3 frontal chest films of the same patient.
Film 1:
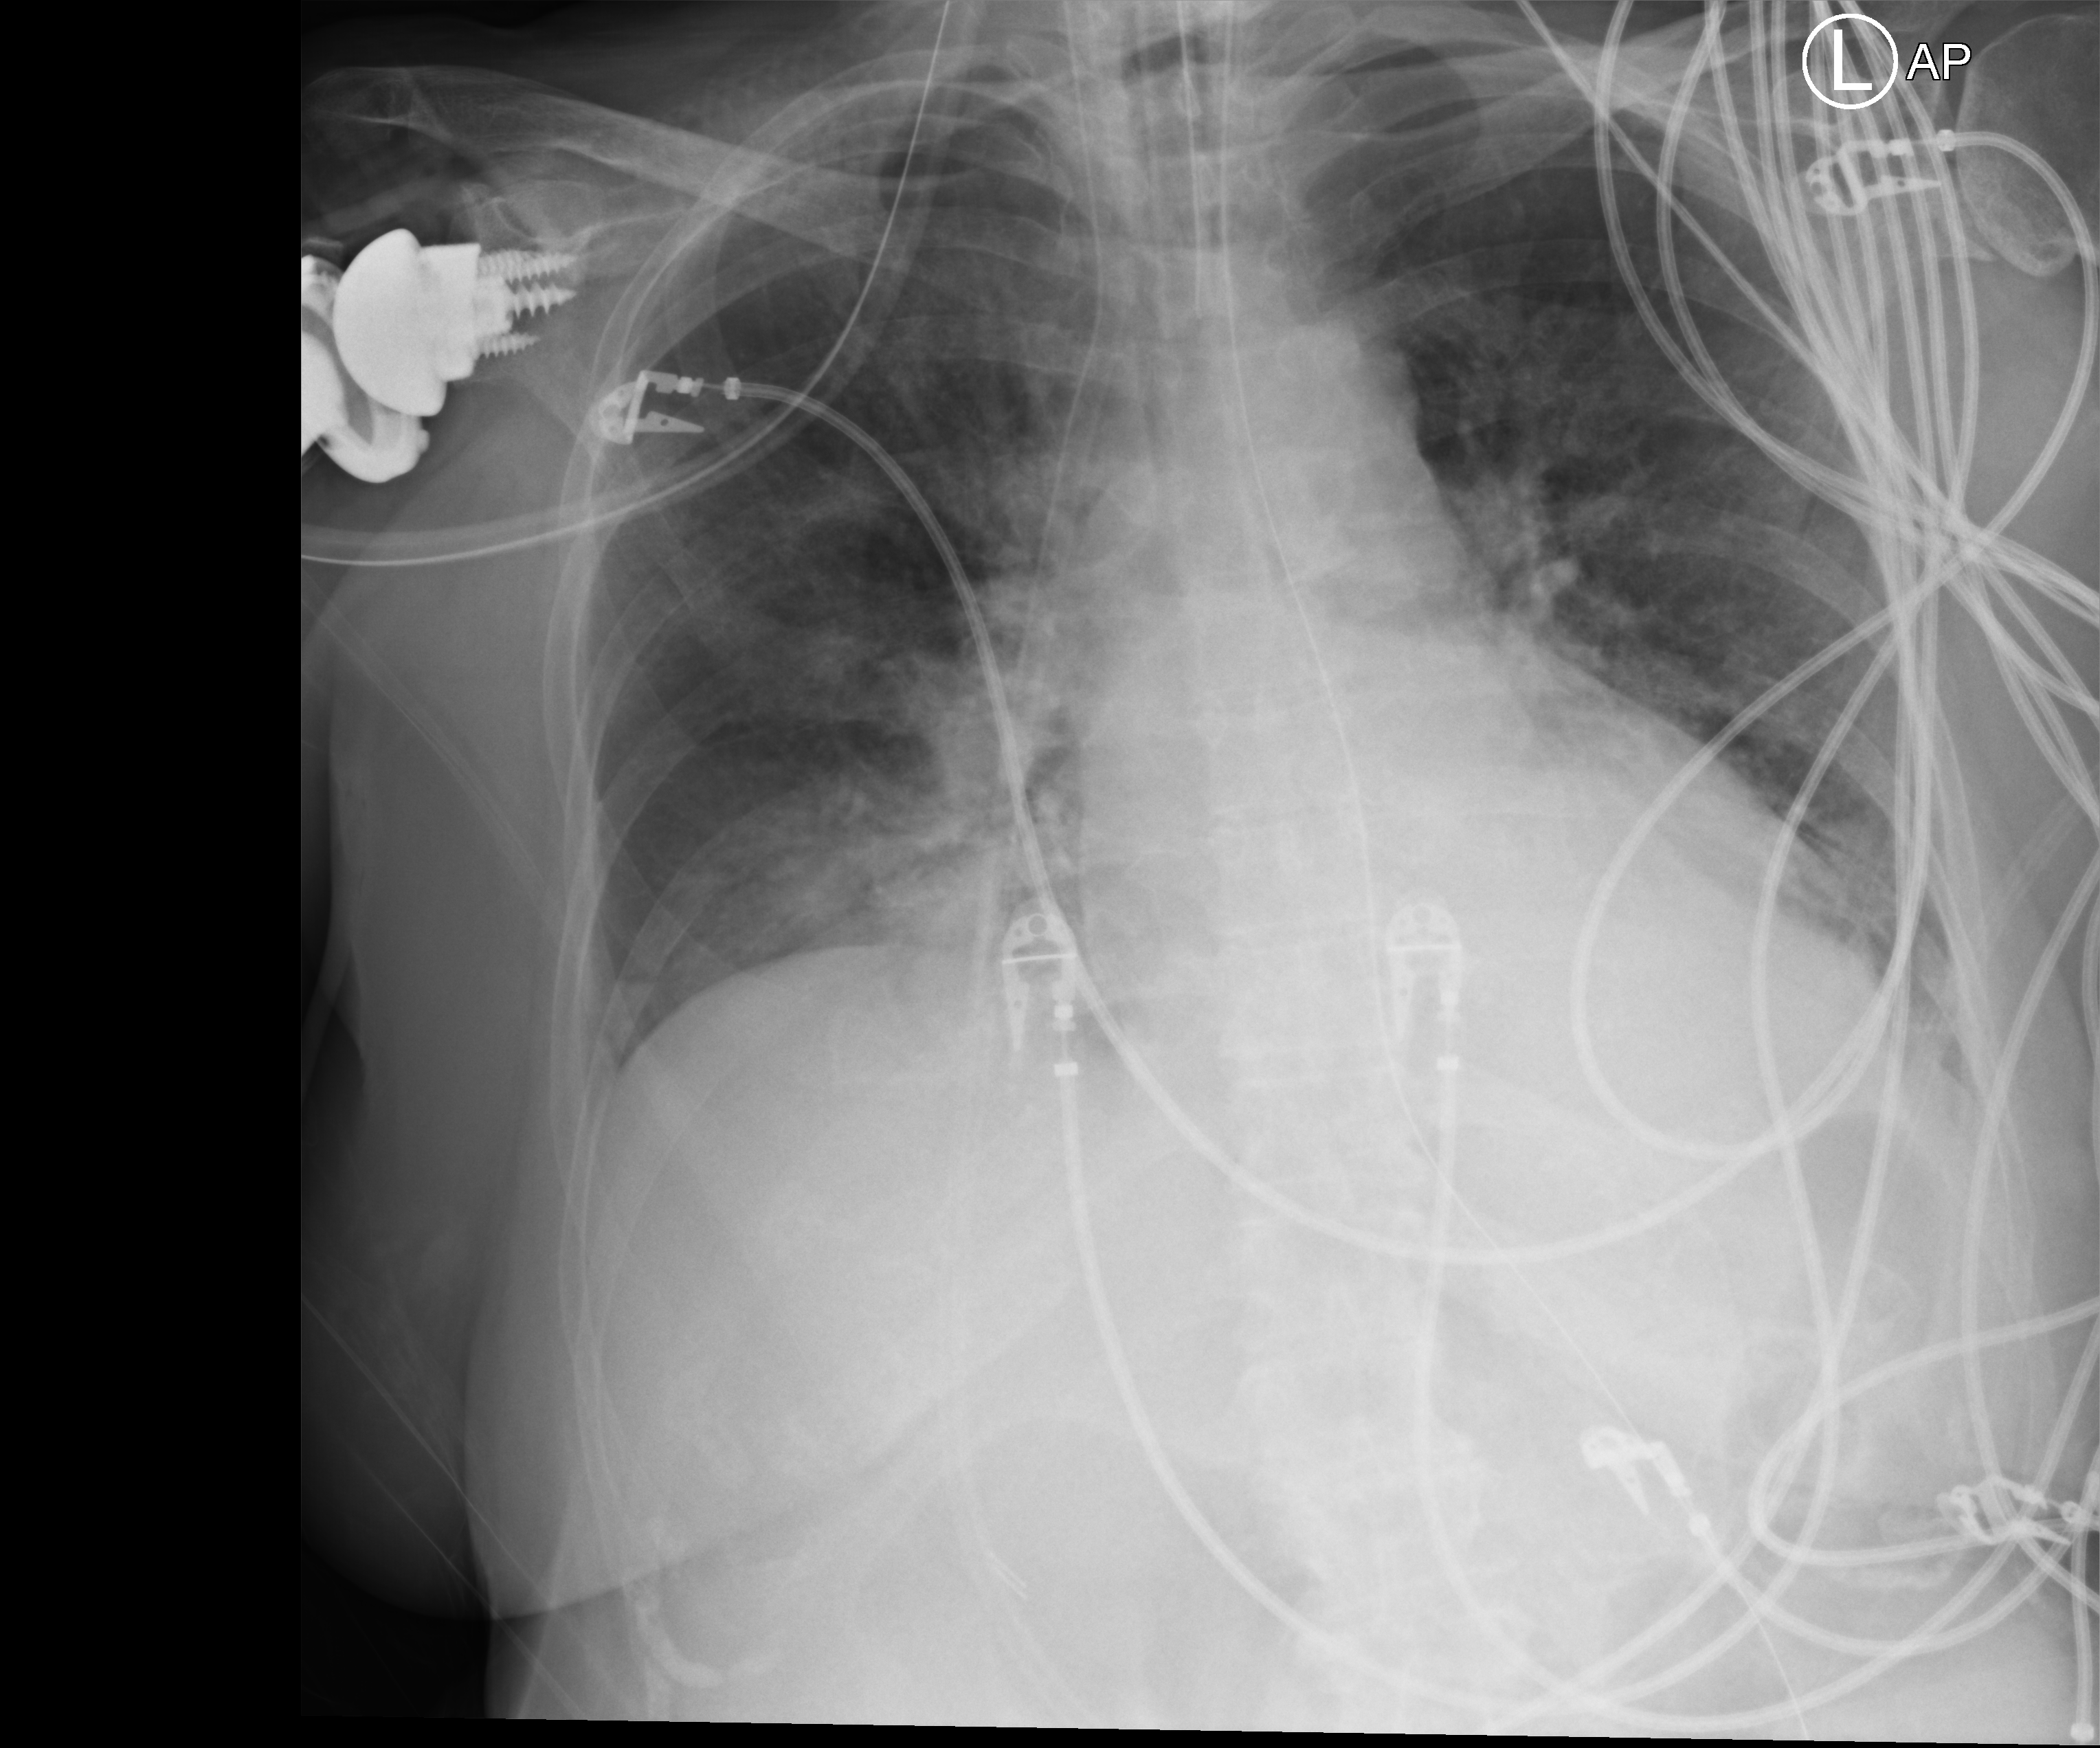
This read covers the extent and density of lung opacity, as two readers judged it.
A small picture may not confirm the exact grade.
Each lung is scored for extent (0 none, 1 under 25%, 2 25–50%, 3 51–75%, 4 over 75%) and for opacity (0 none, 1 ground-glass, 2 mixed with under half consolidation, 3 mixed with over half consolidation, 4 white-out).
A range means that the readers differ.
Right lung extent 1–2, opacity 2; left lung extent 1–2, opacity 2. Mean totals: extent 3 of 8, opacity 4 of 8.
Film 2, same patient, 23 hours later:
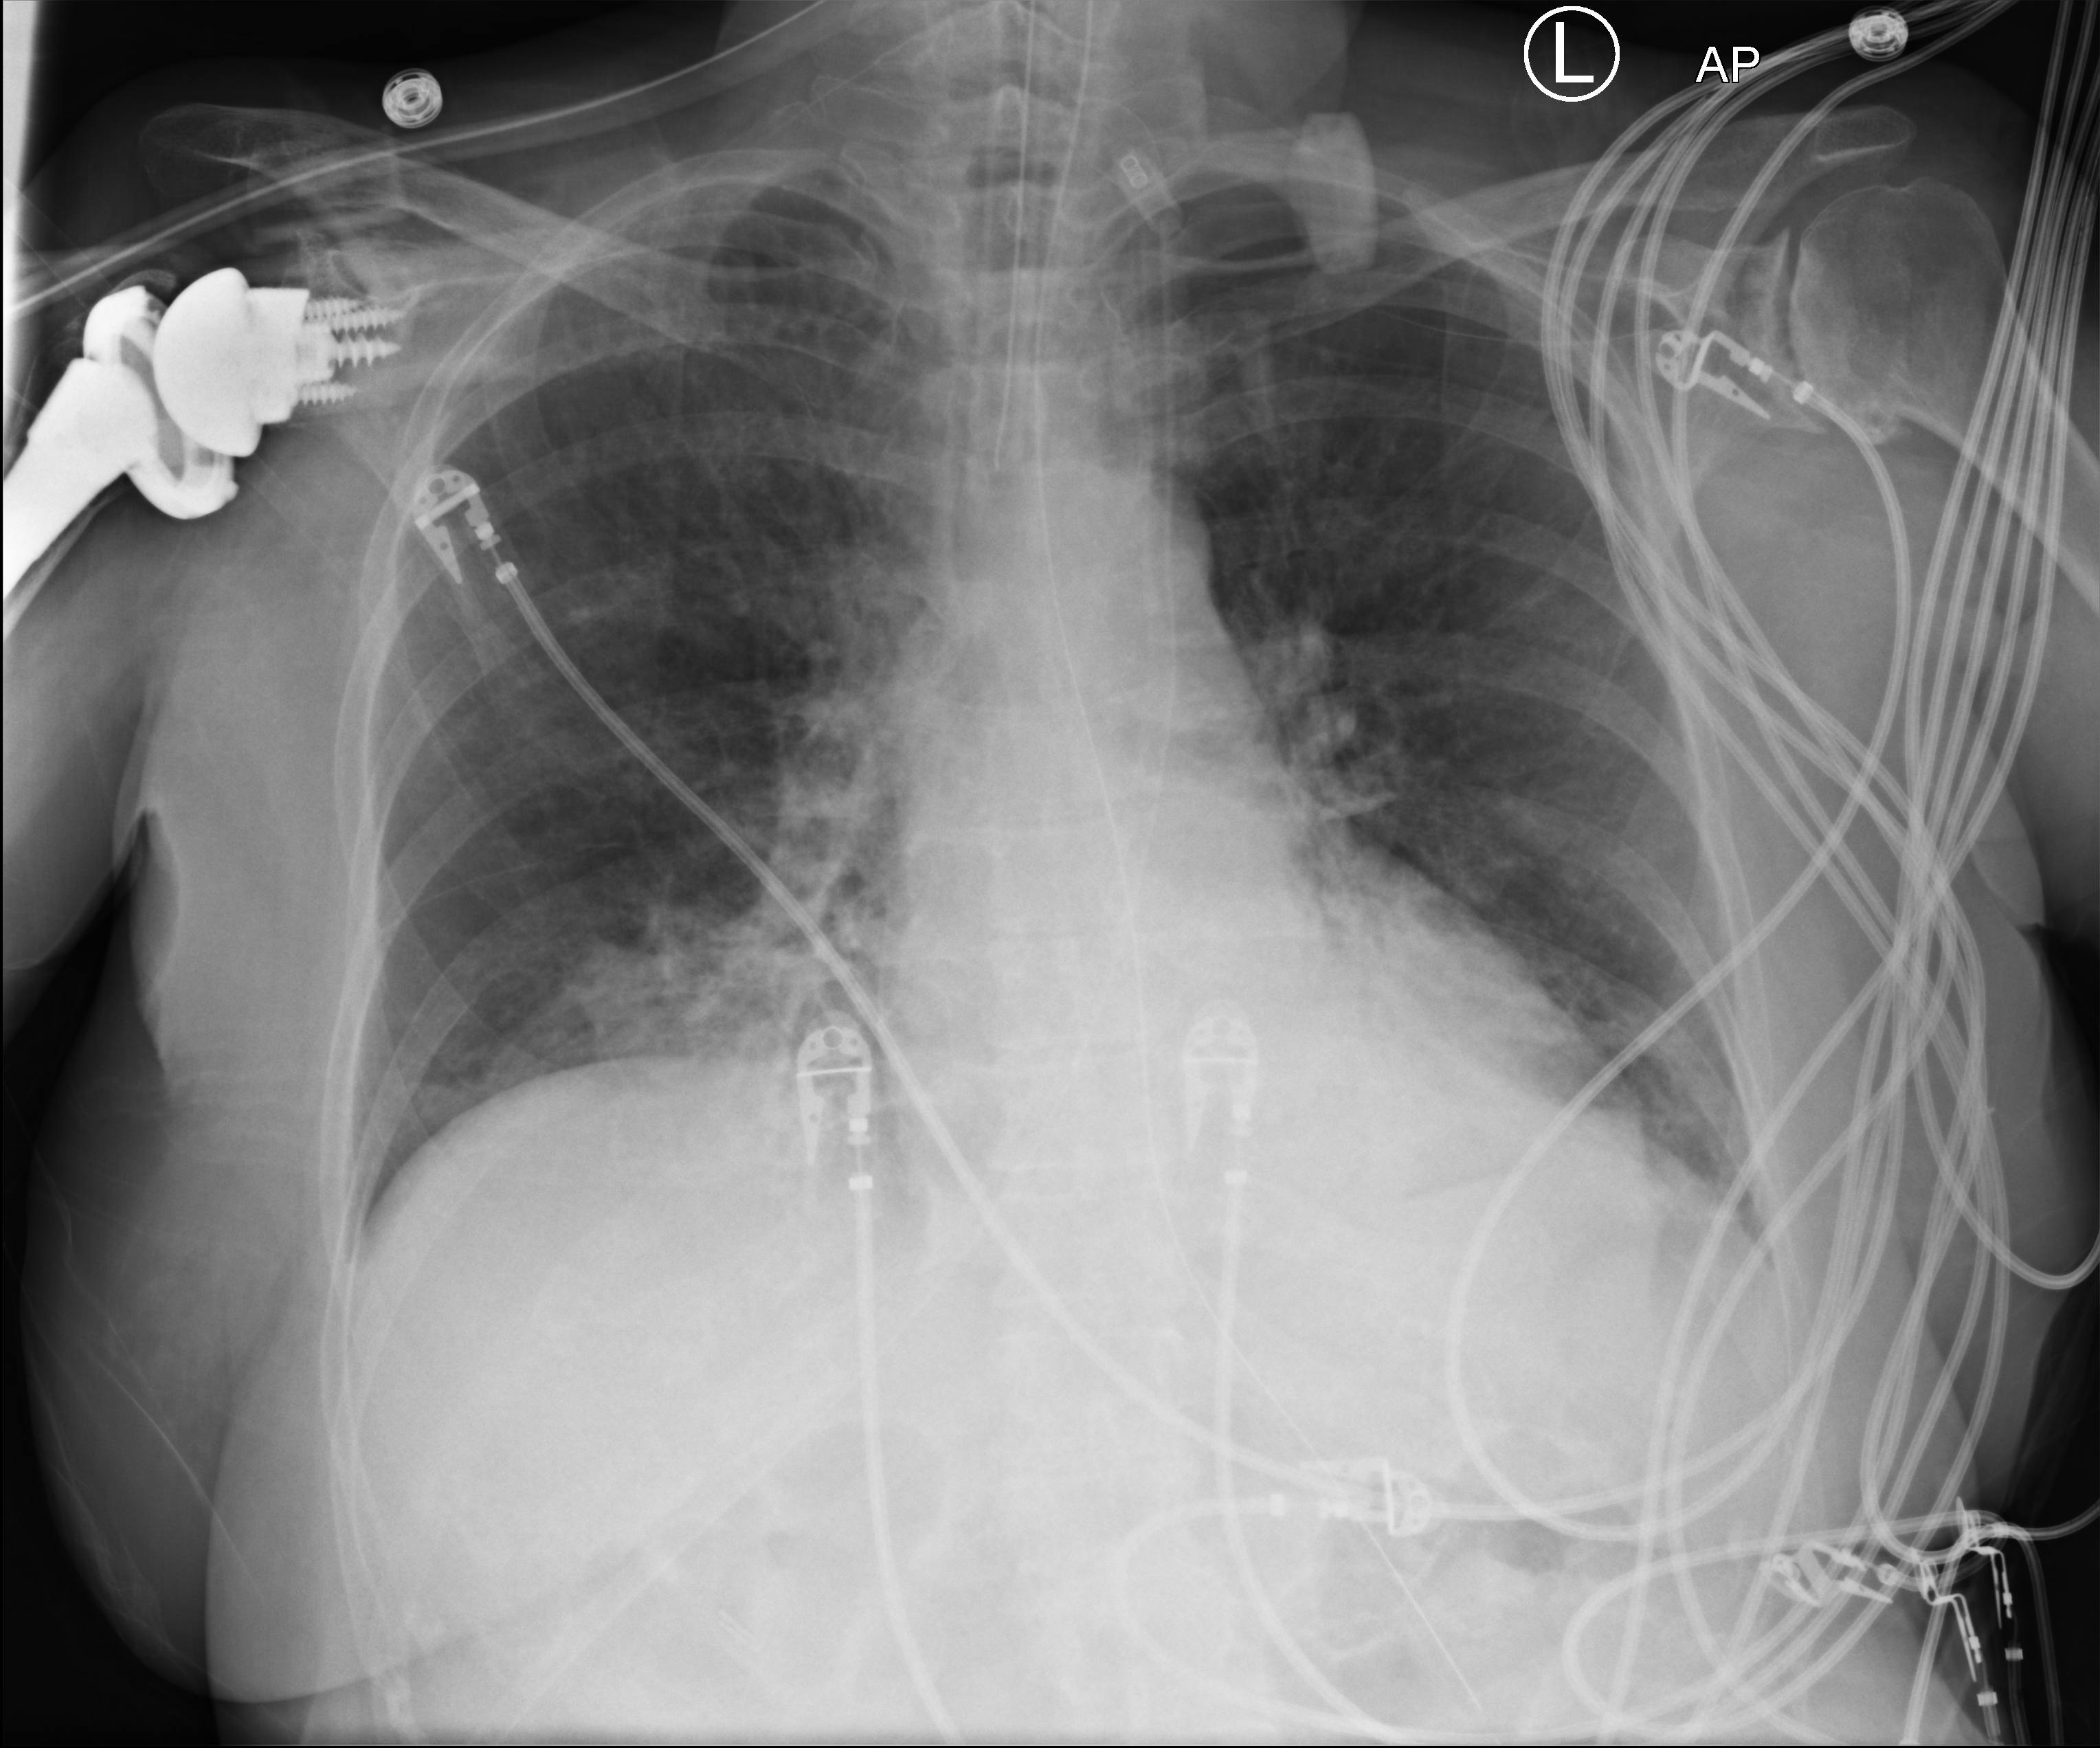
Right lung extent 1–2, opacity 2; left lung extent 1–2, opacity 2. Mean totals: extent 3 of 8, opacity 4 of 8.
Note: bibasilar airspace disease.
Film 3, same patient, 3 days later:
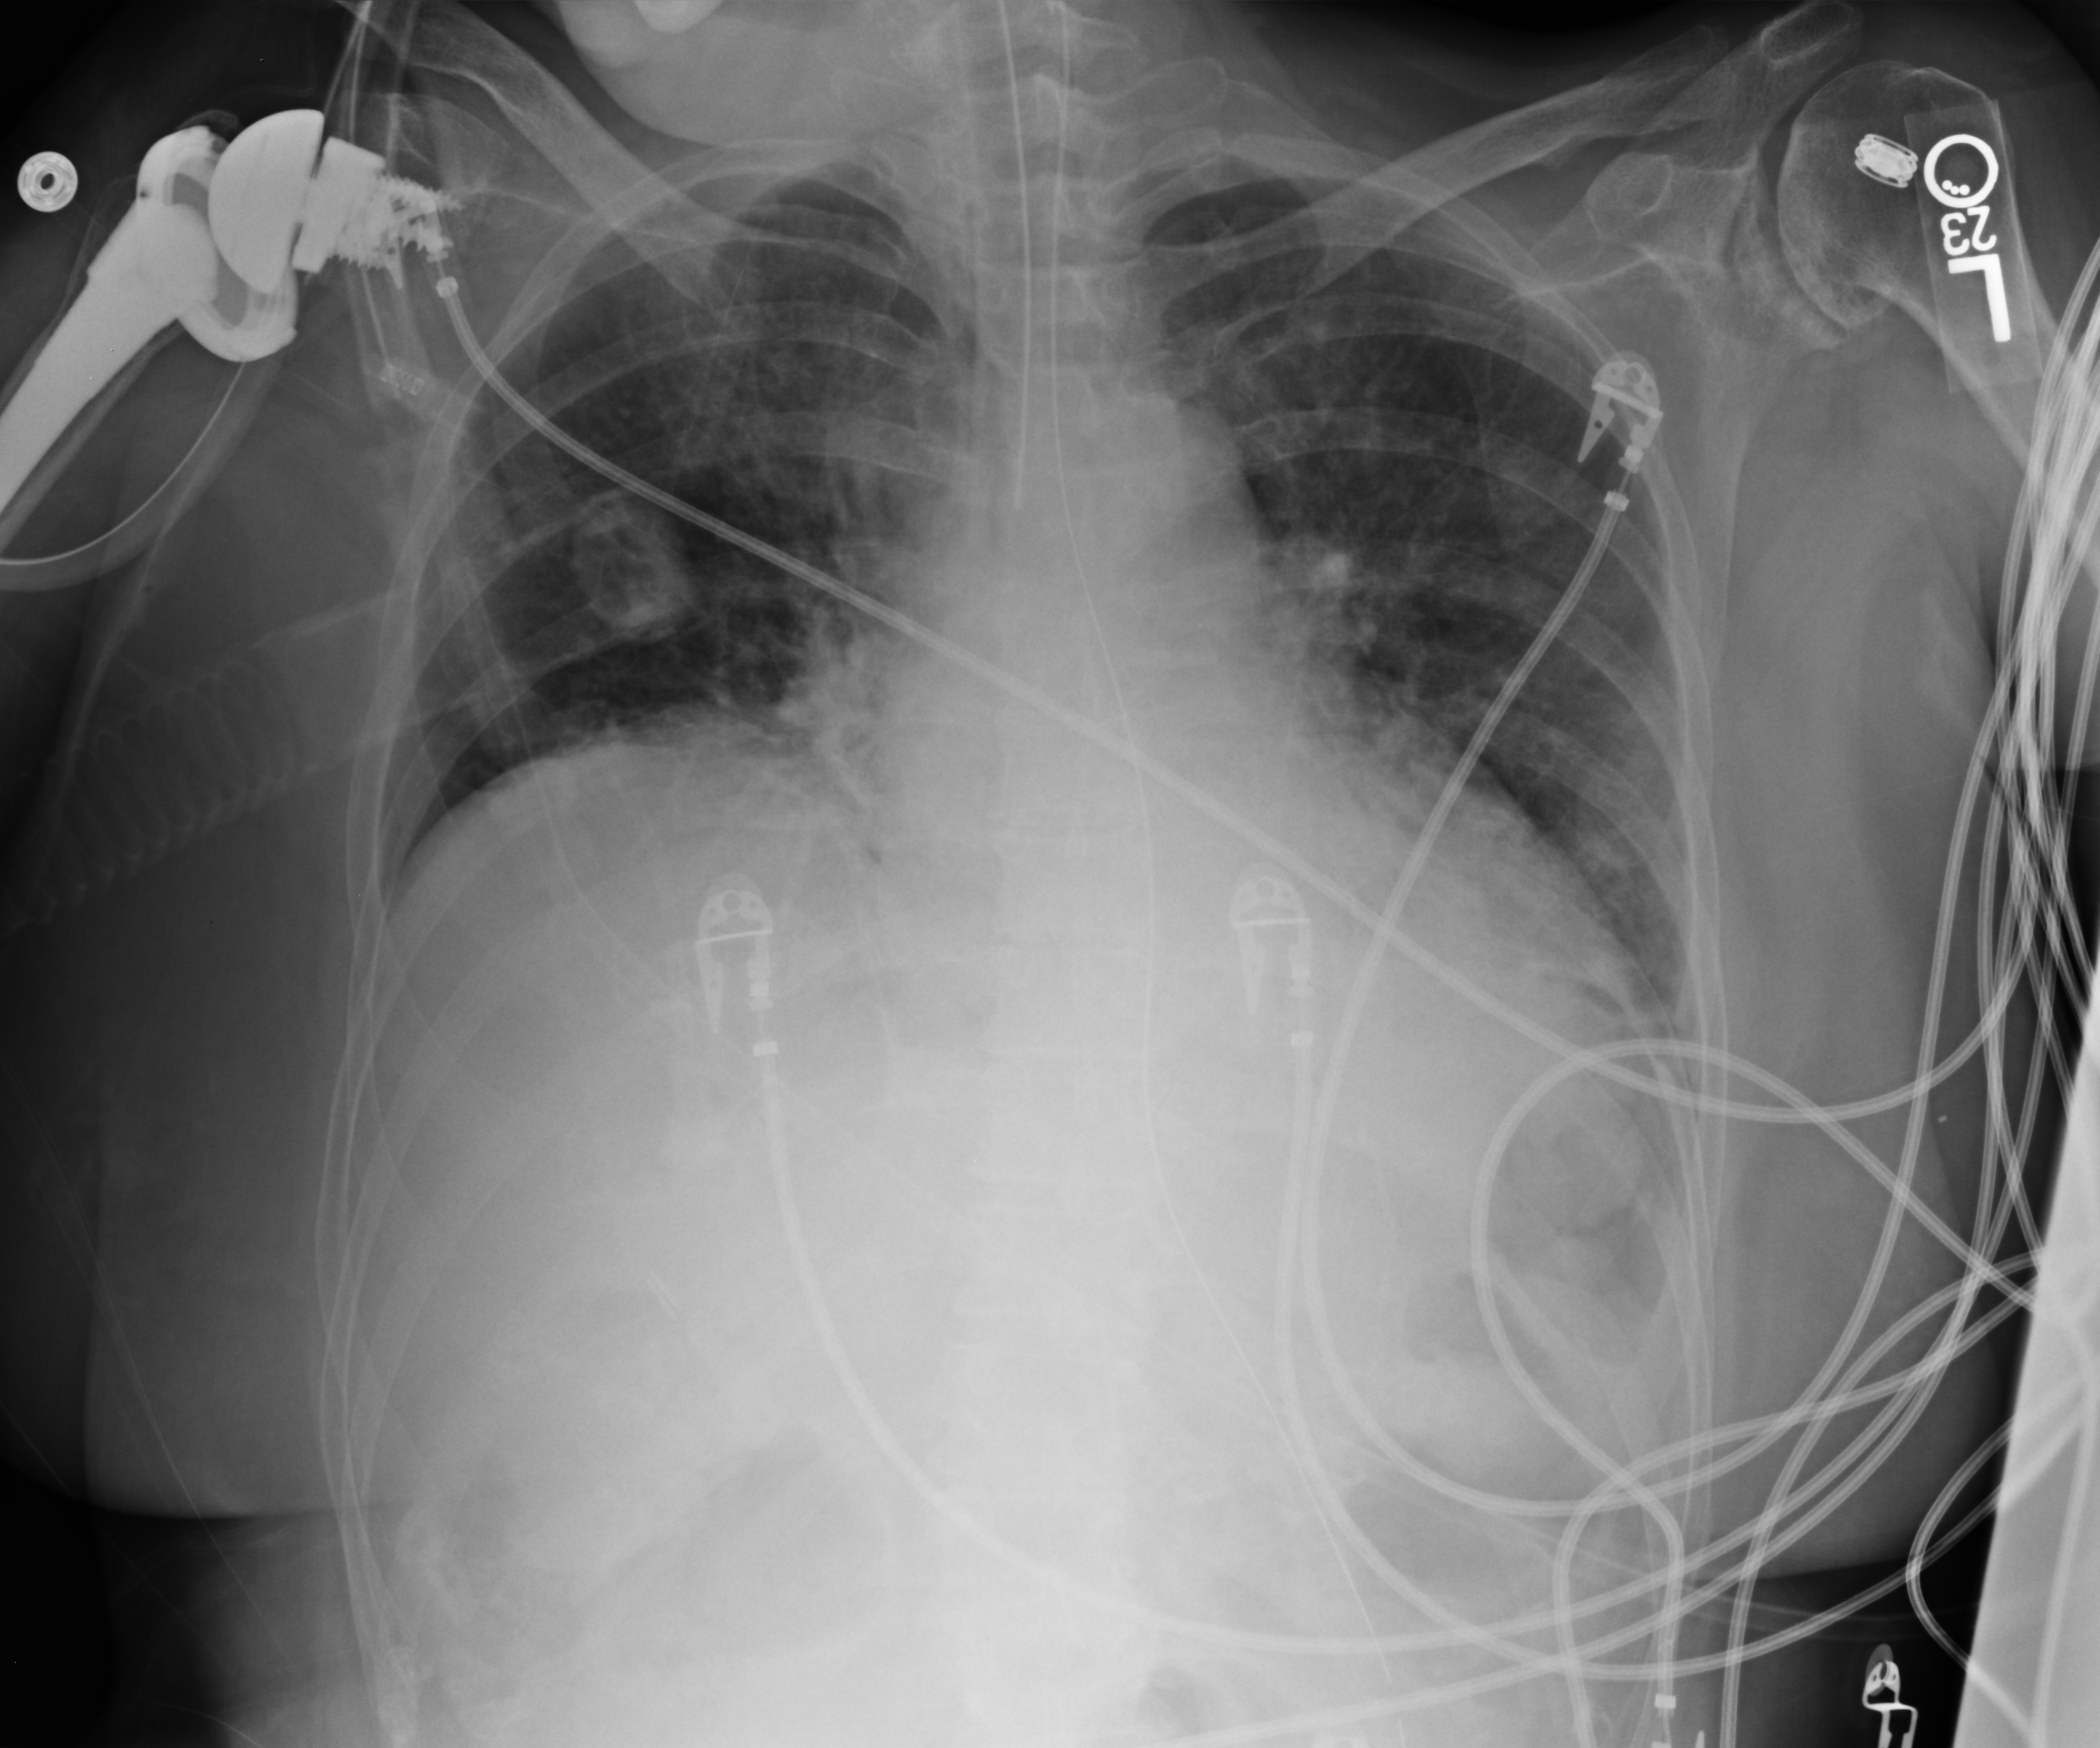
Right lung extent 1, opacity 1–2; left lung extent 1–2, opacity 2. Mean totals: extent 2.5 of 8, opacity 3.5 of 8.
Note: bibasilar airspace disease.
Mean total extent fell from 3 of 8 on the first film to 2.5 on the last.